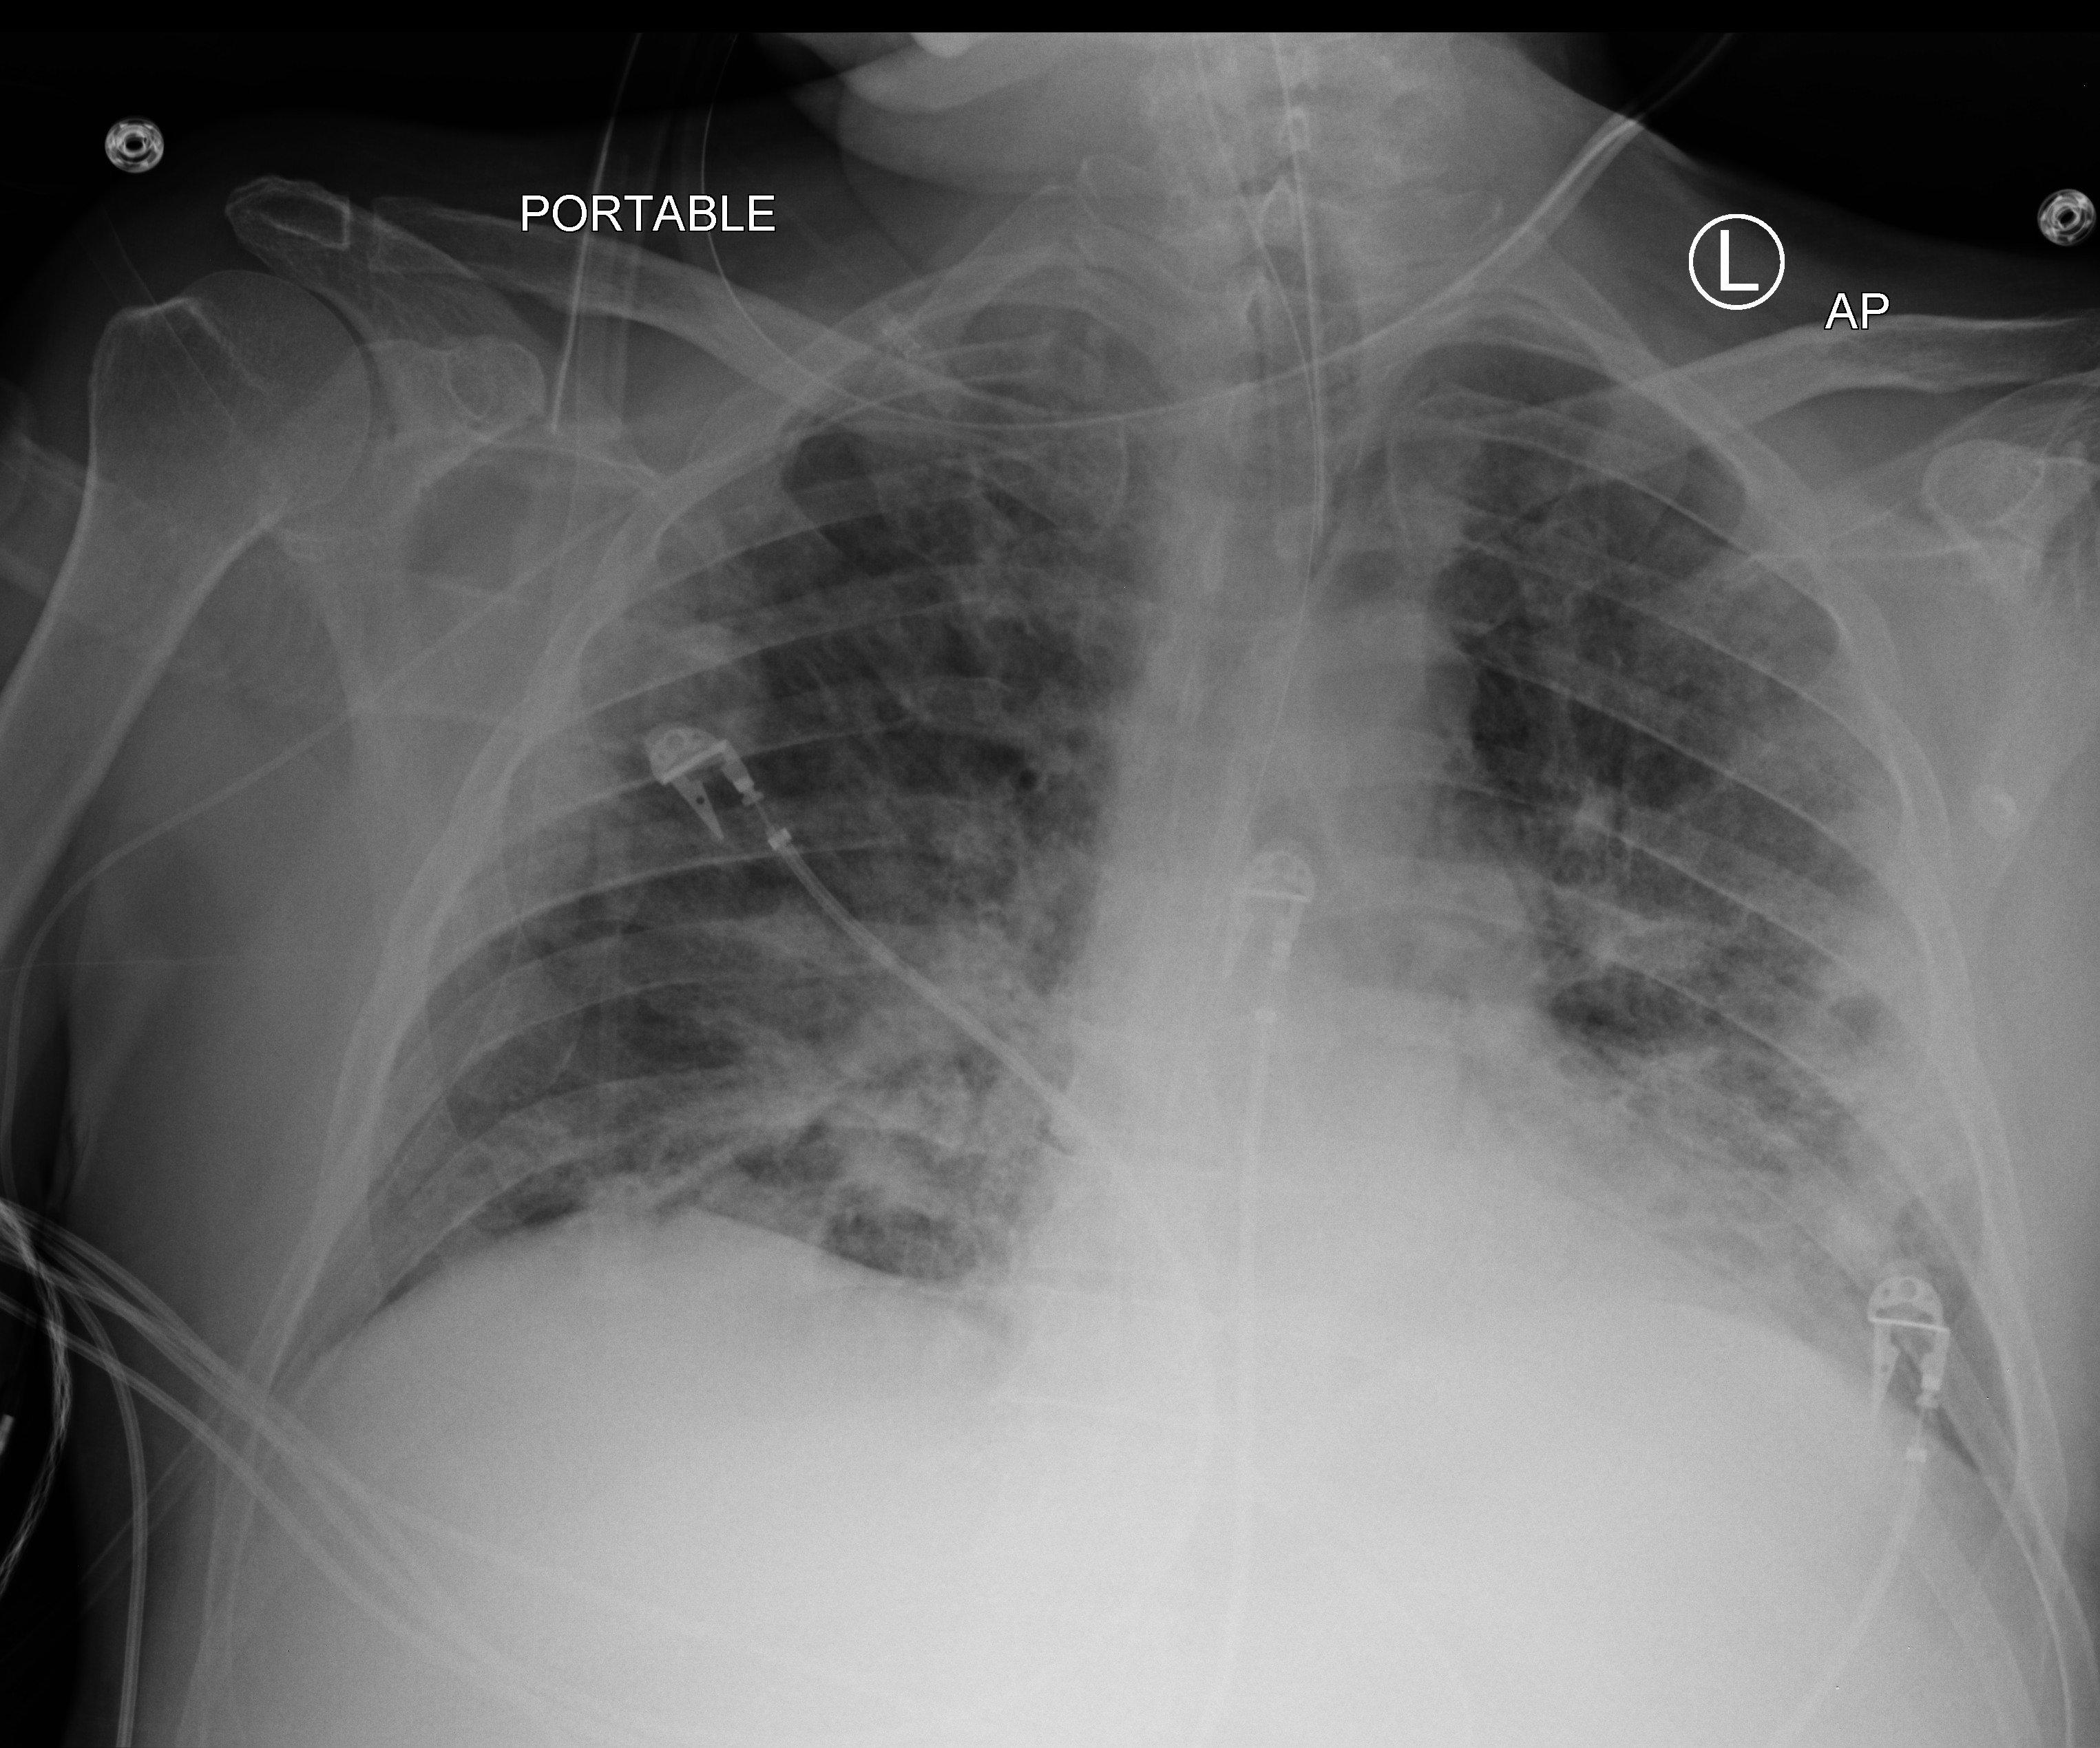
Frontal chest film.
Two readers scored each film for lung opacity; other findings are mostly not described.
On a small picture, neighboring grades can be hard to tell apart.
Right lung: mixed opacity, mostly ground-glass, involving 51–100% (readers differ). Left lung: mixed opacity, mostly ground-glass, involving 51–75%.